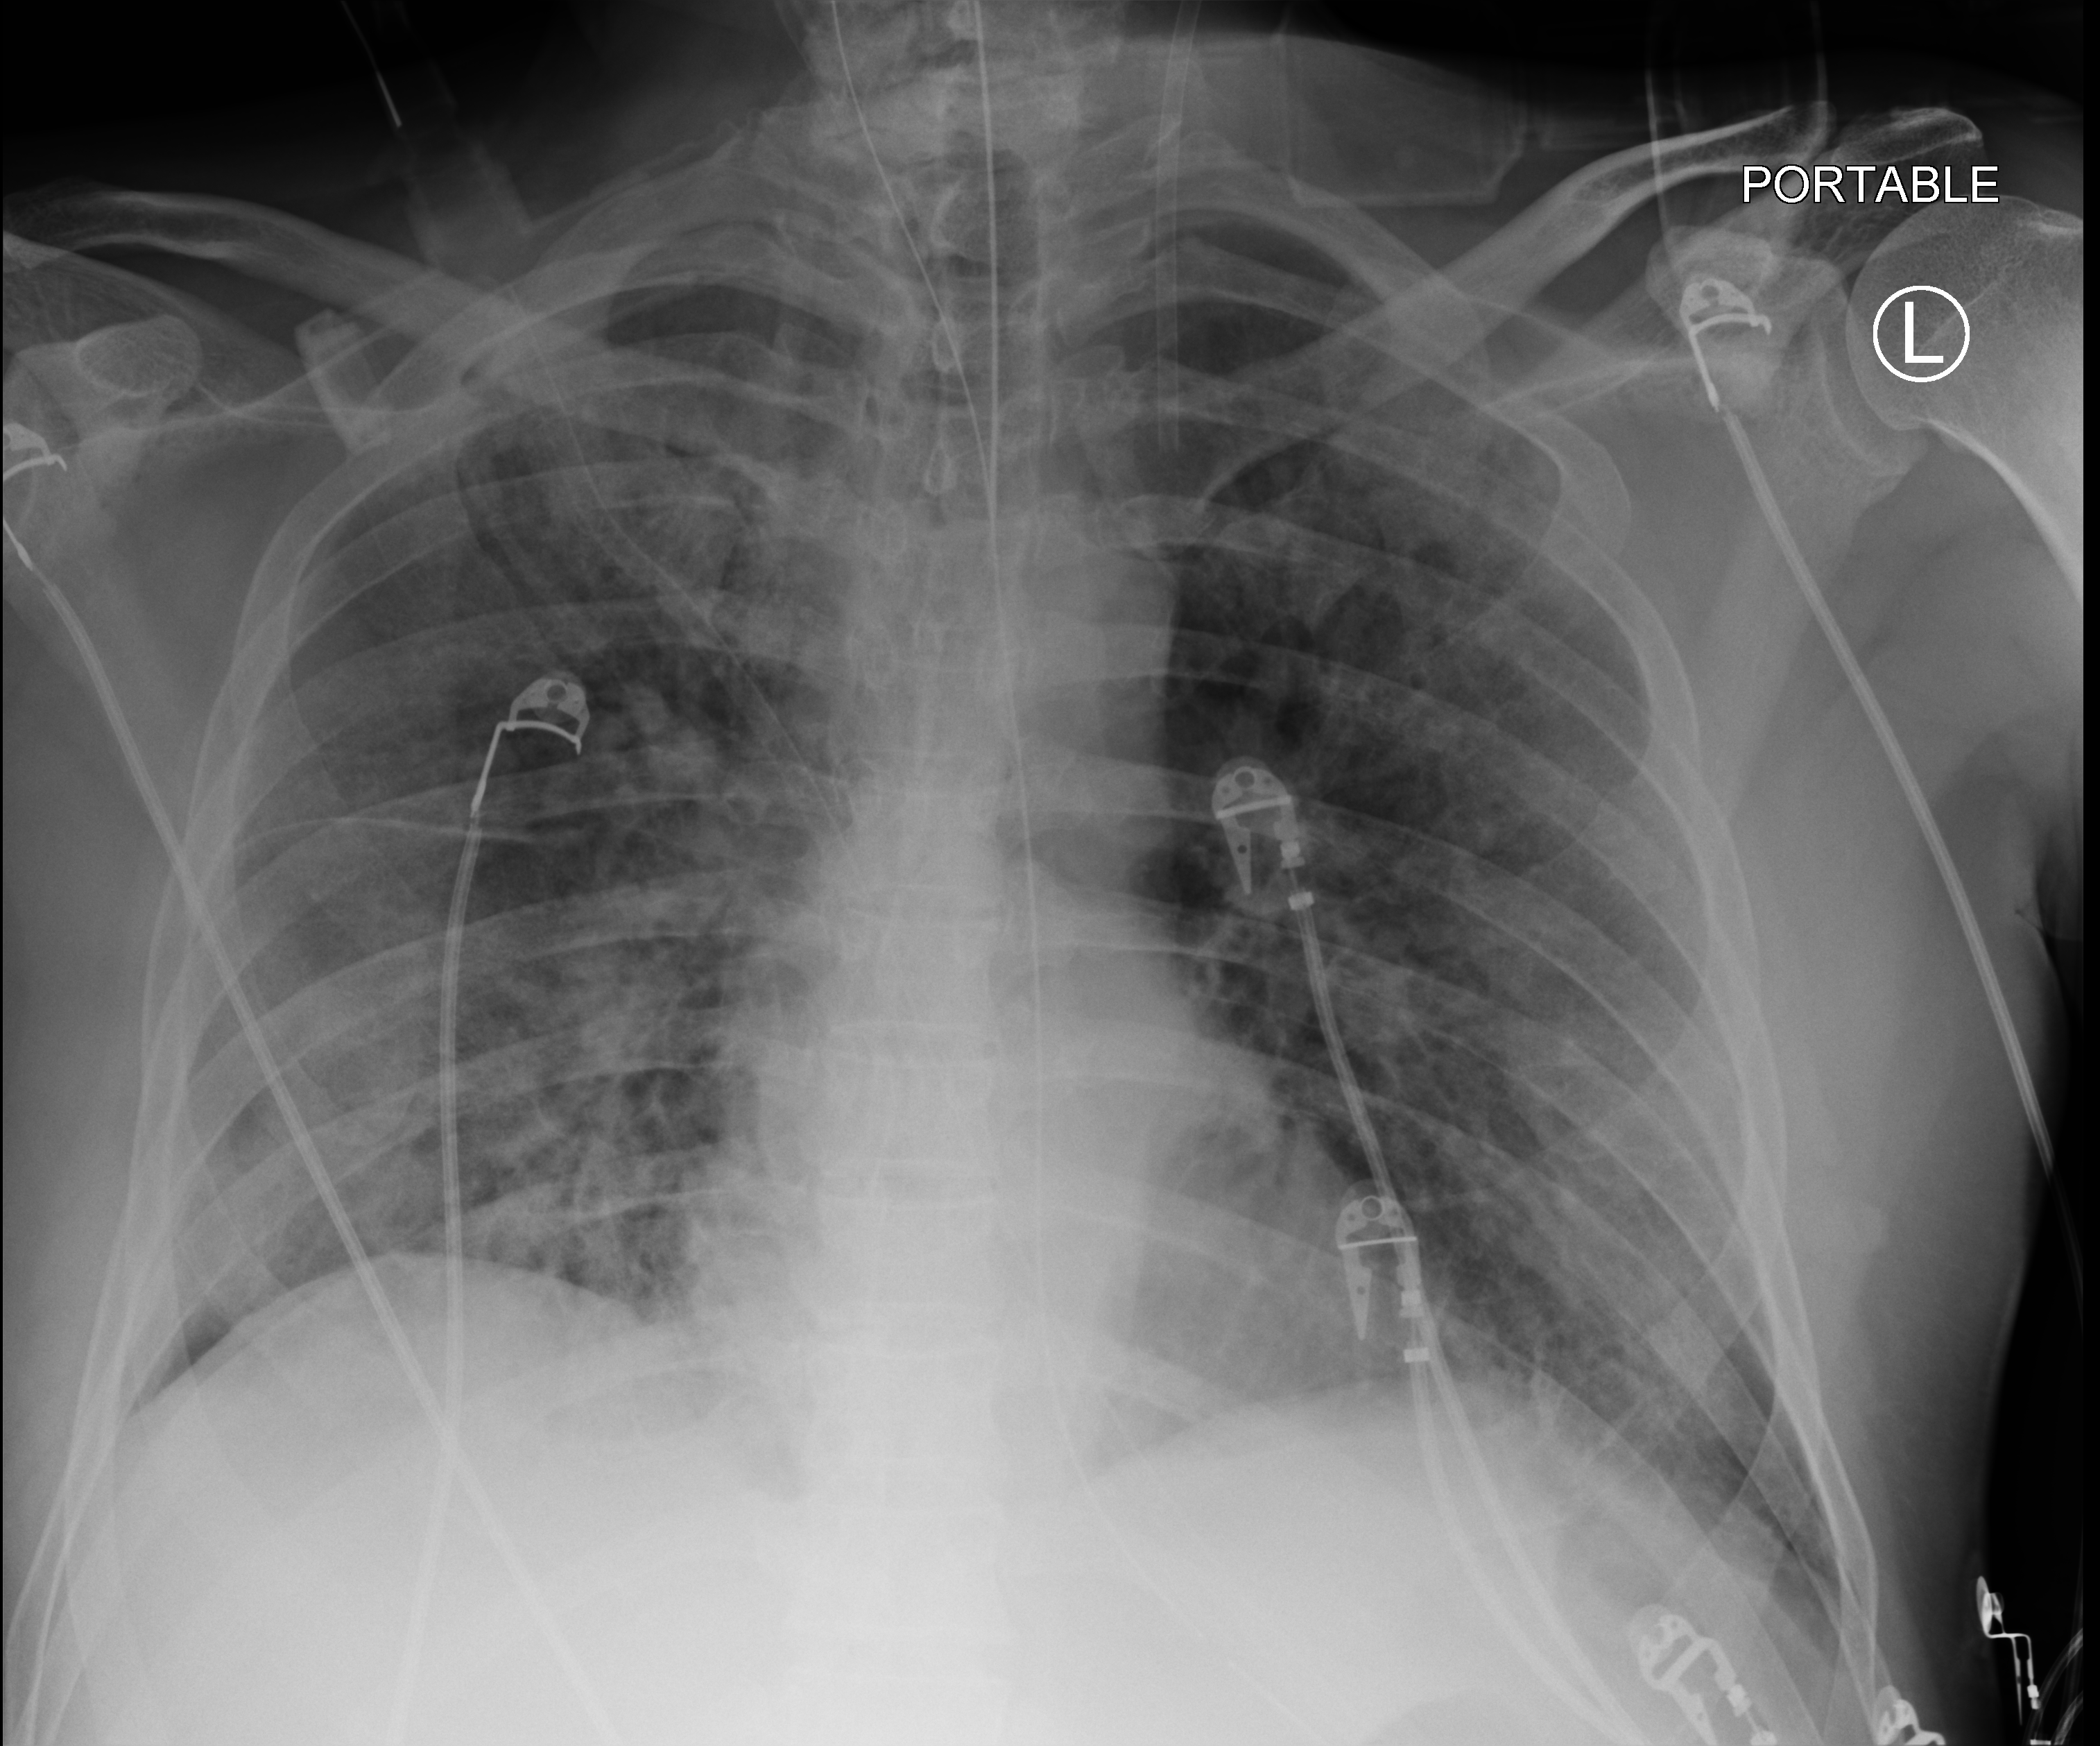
Frontal chest film.
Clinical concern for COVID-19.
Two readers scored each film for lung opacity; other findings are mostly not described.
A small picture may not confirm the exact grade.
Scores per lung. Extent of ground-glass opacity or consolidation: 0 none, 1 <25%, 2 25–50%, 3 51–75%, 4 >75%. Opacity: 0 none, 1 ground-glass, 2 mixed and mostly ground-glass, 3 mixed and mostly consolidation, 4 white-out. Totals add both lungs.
Reader 1: extent right 4, left 4 (total 8); opacity right 2, left 2 (total 4).
Reader 2: extent right 4, left 4 (total 8); opacity right 2, left 2 (total 4).